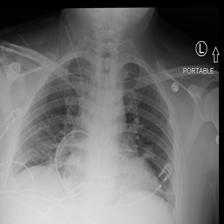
Chest X-ray, frontal view.
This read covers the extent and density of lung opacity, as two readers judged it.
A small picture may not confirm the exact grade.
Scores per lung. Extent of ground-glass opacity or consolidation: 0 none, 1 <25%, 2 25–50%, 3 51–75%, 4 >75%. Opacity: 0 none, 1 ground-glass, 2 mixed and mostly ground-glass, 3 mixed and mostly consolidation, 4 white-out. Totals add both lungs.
Reader 1: extent right 2, left 2 (total 4); opacity right 2, left 2 (total 4).
Reader 2: extent right 2, left 1 (total 3); opacity right 2, left 2 (total 4).